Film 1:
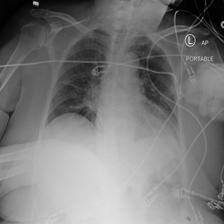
Chest X-ray, frontal view.
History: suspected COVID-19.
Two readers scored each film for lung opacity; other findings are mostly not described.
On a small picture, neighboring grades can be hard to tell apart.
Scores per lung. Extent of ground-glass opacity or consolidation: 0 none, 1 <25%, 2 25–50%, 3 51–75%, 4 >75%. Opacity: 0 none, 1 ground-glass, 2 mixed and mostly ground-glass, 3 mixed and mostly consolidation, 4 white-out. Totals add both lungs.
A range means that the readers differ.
Right lung extent 0, opacity 0; left lung extent 1, opacity 1. Mean totals: extent 1 of 8, opacity 1 of 8.
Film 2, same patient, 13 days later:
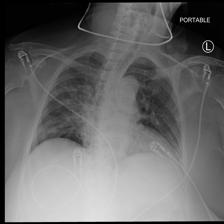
Right lung extent 3–4, opacity 2–3; left lung extent 0–1, opacity 0–2. Mean totals: extent 4 of 8, opacity 3.5 of 8.
Mean total extent rose from 1 of 8 on the first film to 4 on the last.